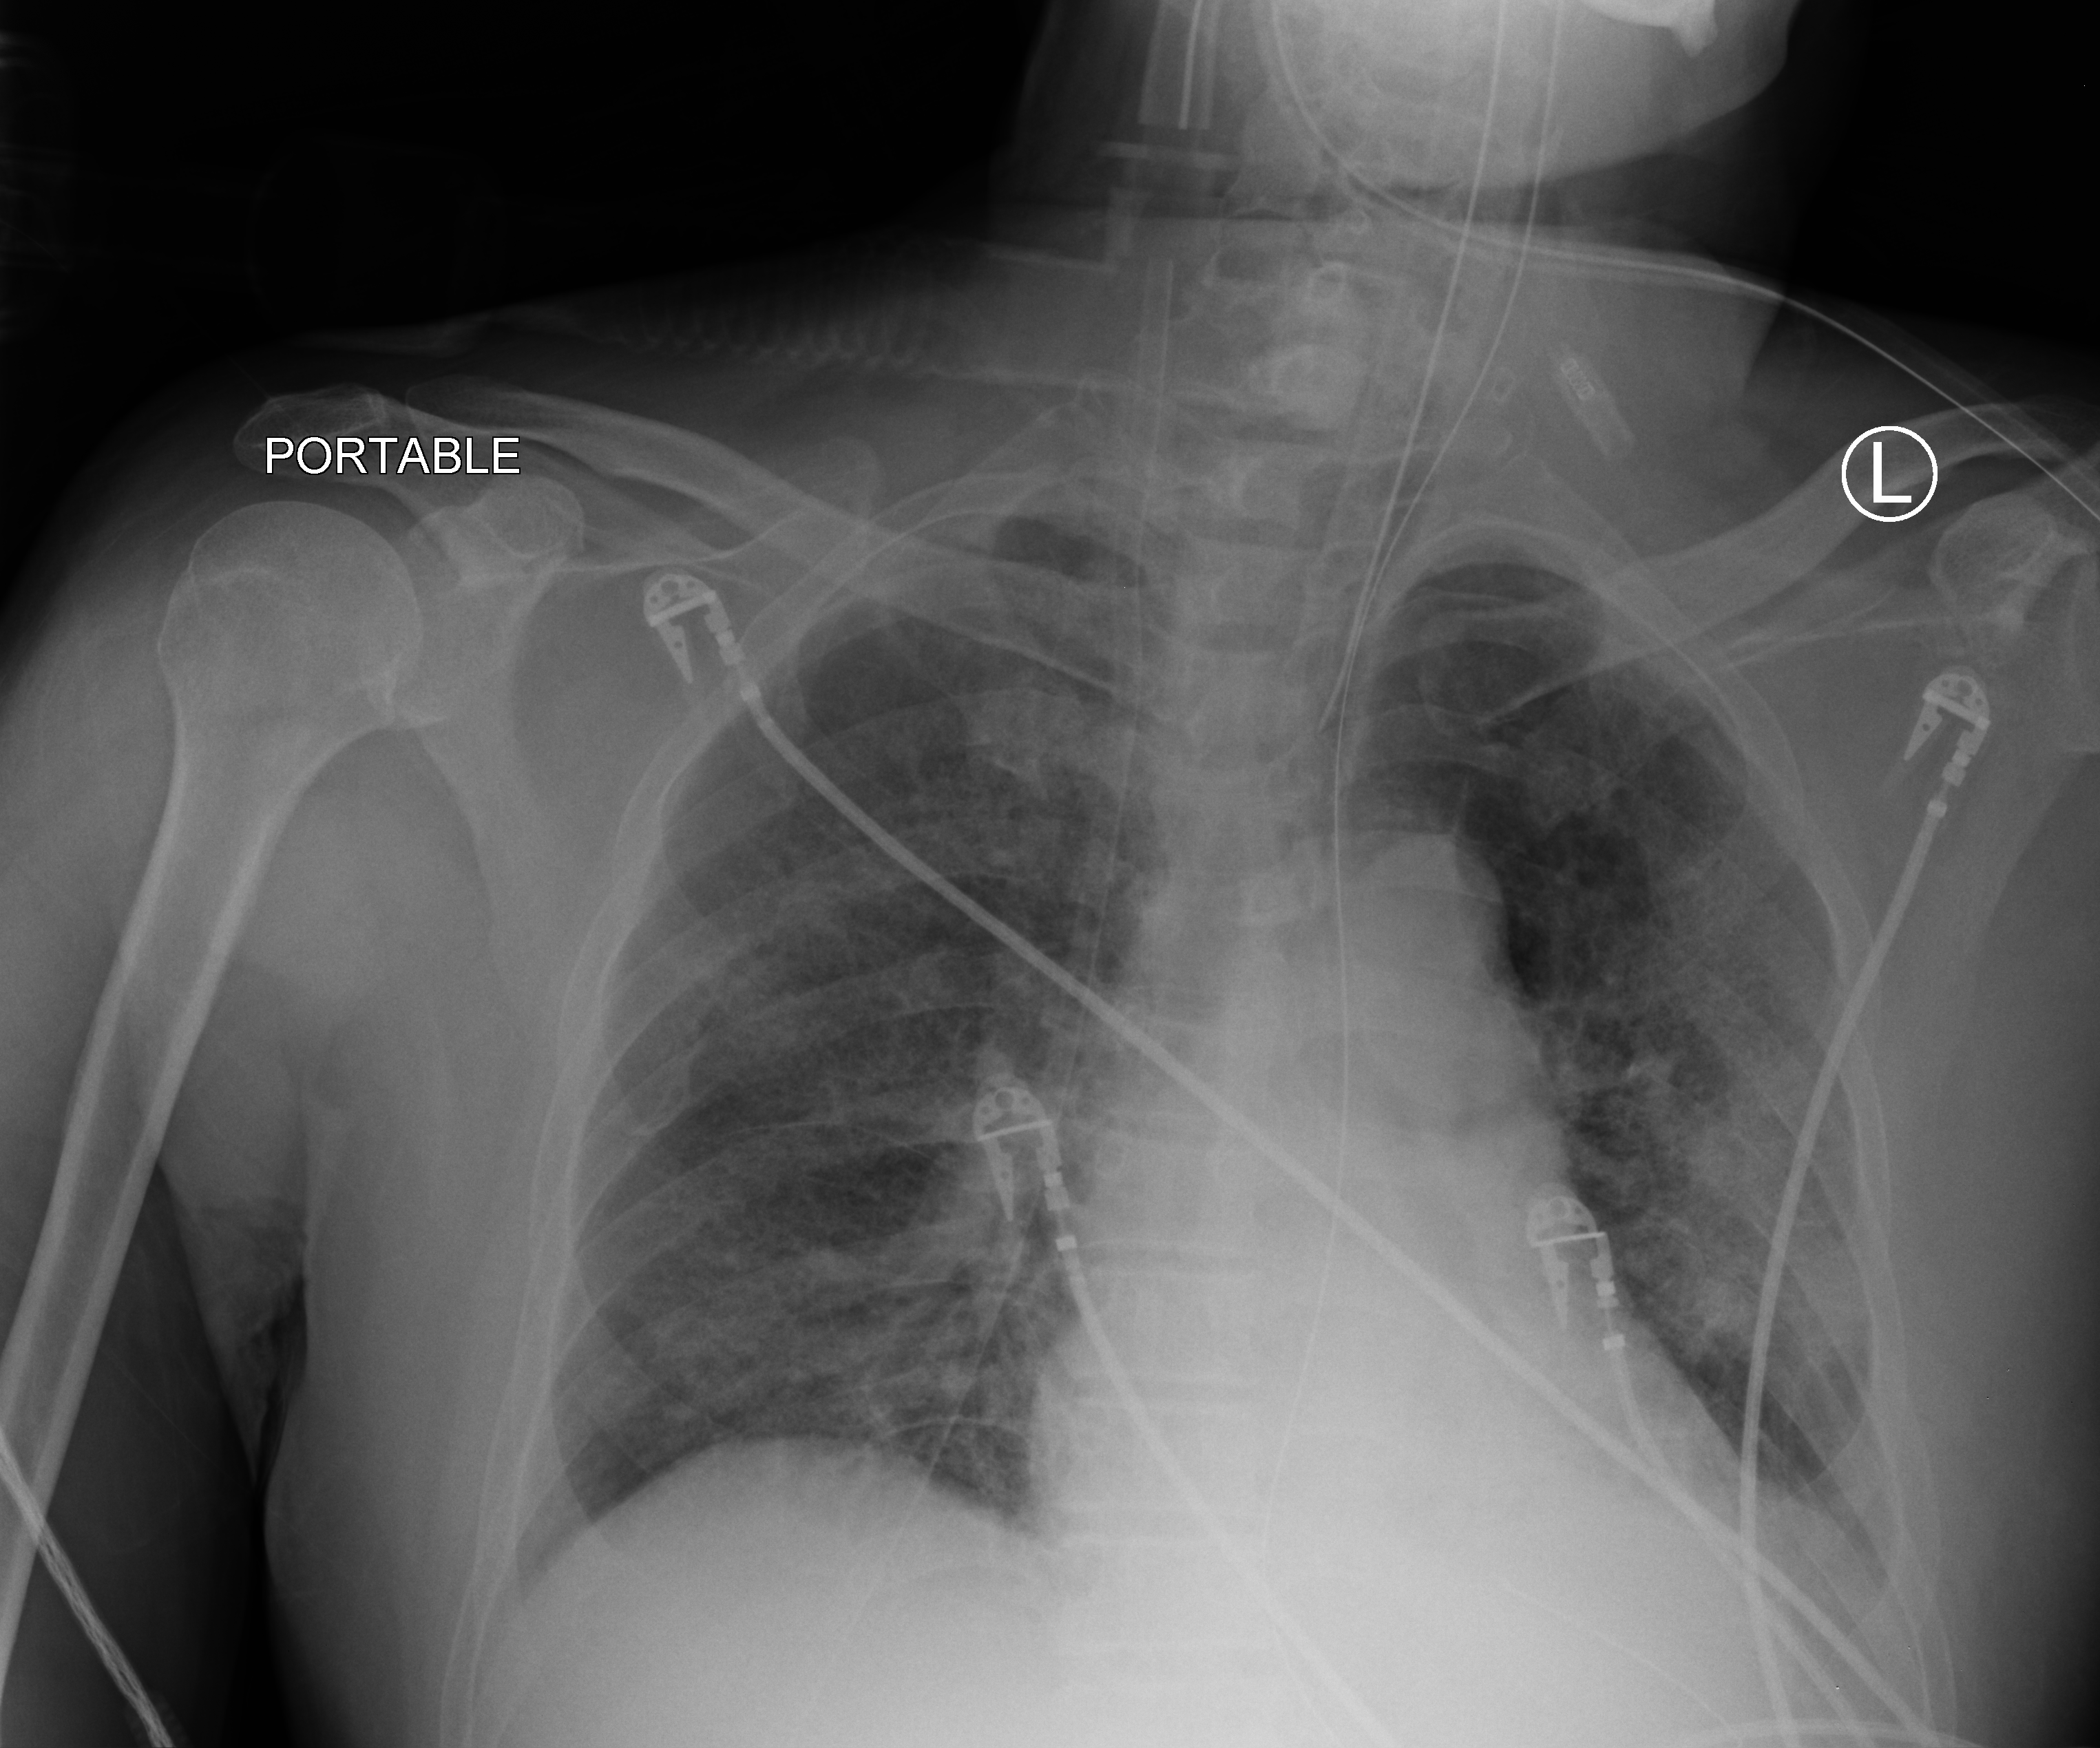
Frontal chest film.
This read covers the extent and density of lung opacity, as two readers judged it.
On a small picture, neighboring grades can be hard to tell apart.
Right lung: ground-glass opacity, involving 25–75% (readers differ). Left lung: one reader saw ground-glass opacity, involving 51–75%; the other saw mixed opacity, mostly ground-glass, involving 51–75%.